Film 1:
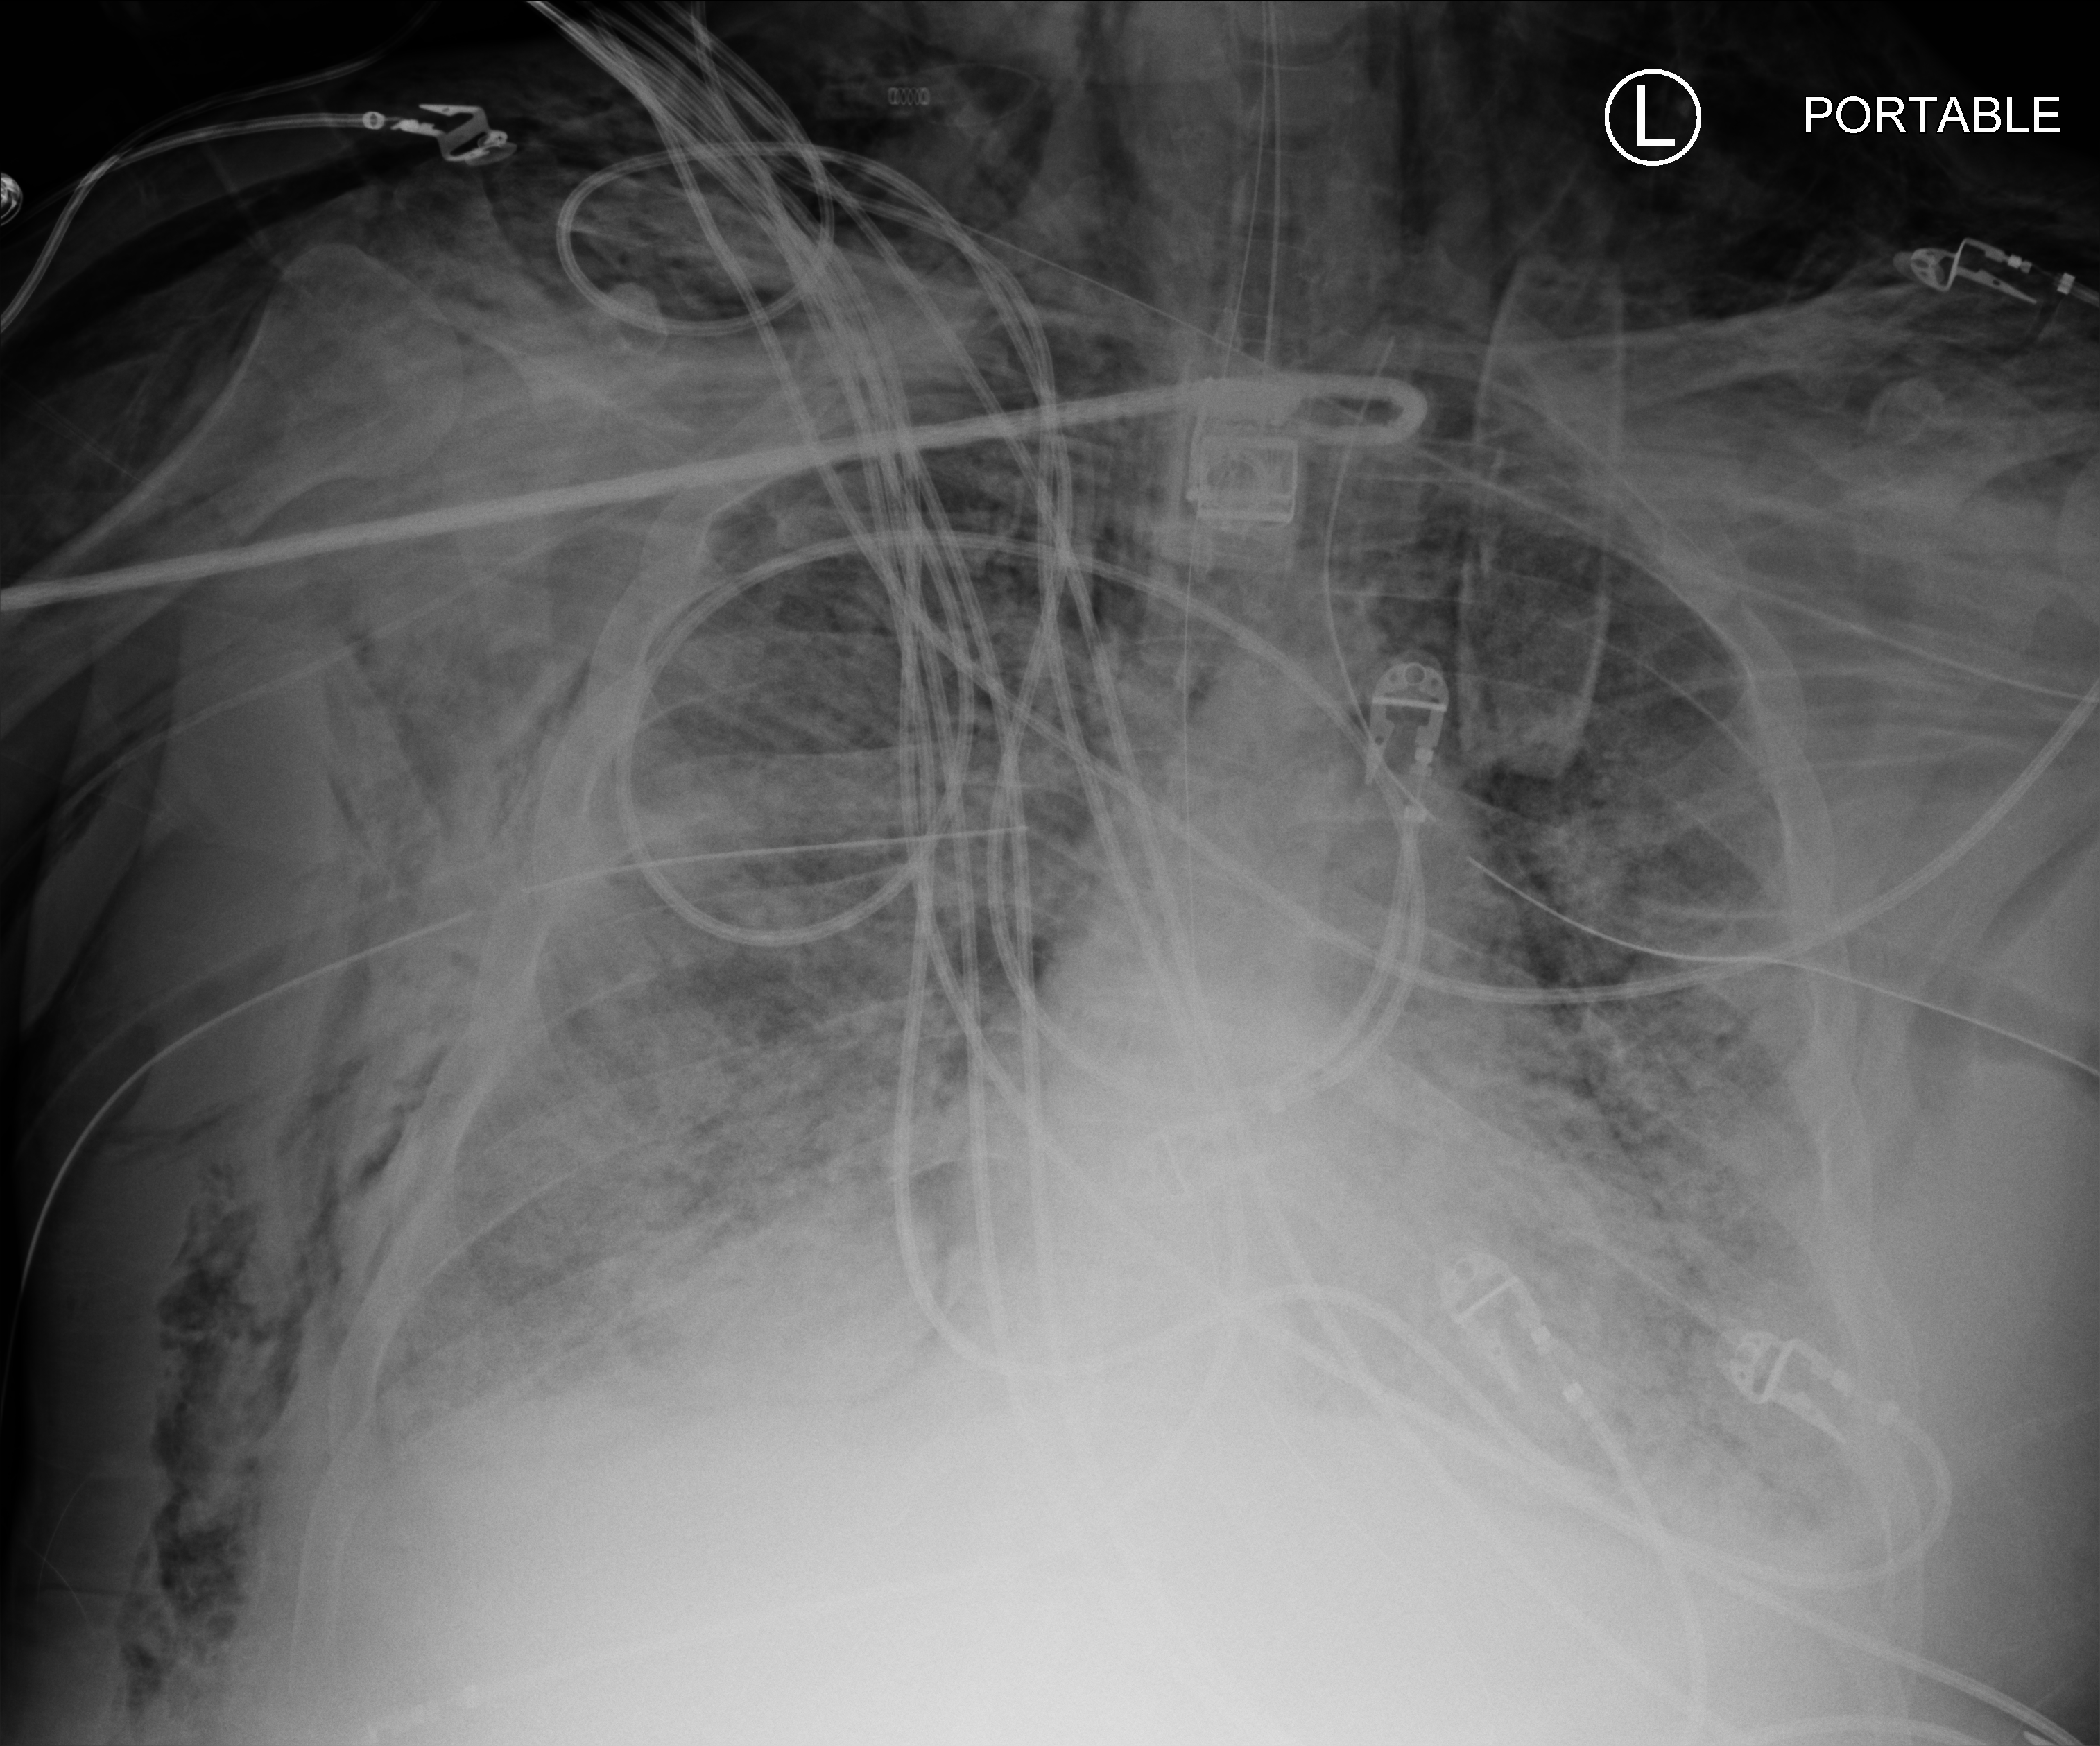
Chest X-ray, frontal view.
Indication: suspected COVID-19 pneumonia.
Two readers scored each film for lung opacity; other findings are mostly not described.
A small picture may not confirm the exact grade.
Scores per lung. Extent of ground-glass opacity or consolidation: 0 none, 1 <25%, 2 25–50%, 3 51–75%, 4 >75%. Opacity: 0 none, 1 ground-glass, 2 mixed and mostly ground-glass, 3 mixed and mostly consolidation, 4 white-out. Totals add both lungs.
Reader 1: extent right 4, left 4 (total 8); opacity right 3, left 3 (total 6).
Reader 2: extent right 4, left 3 (total 7); opacity right 3, left 3 (total 6).
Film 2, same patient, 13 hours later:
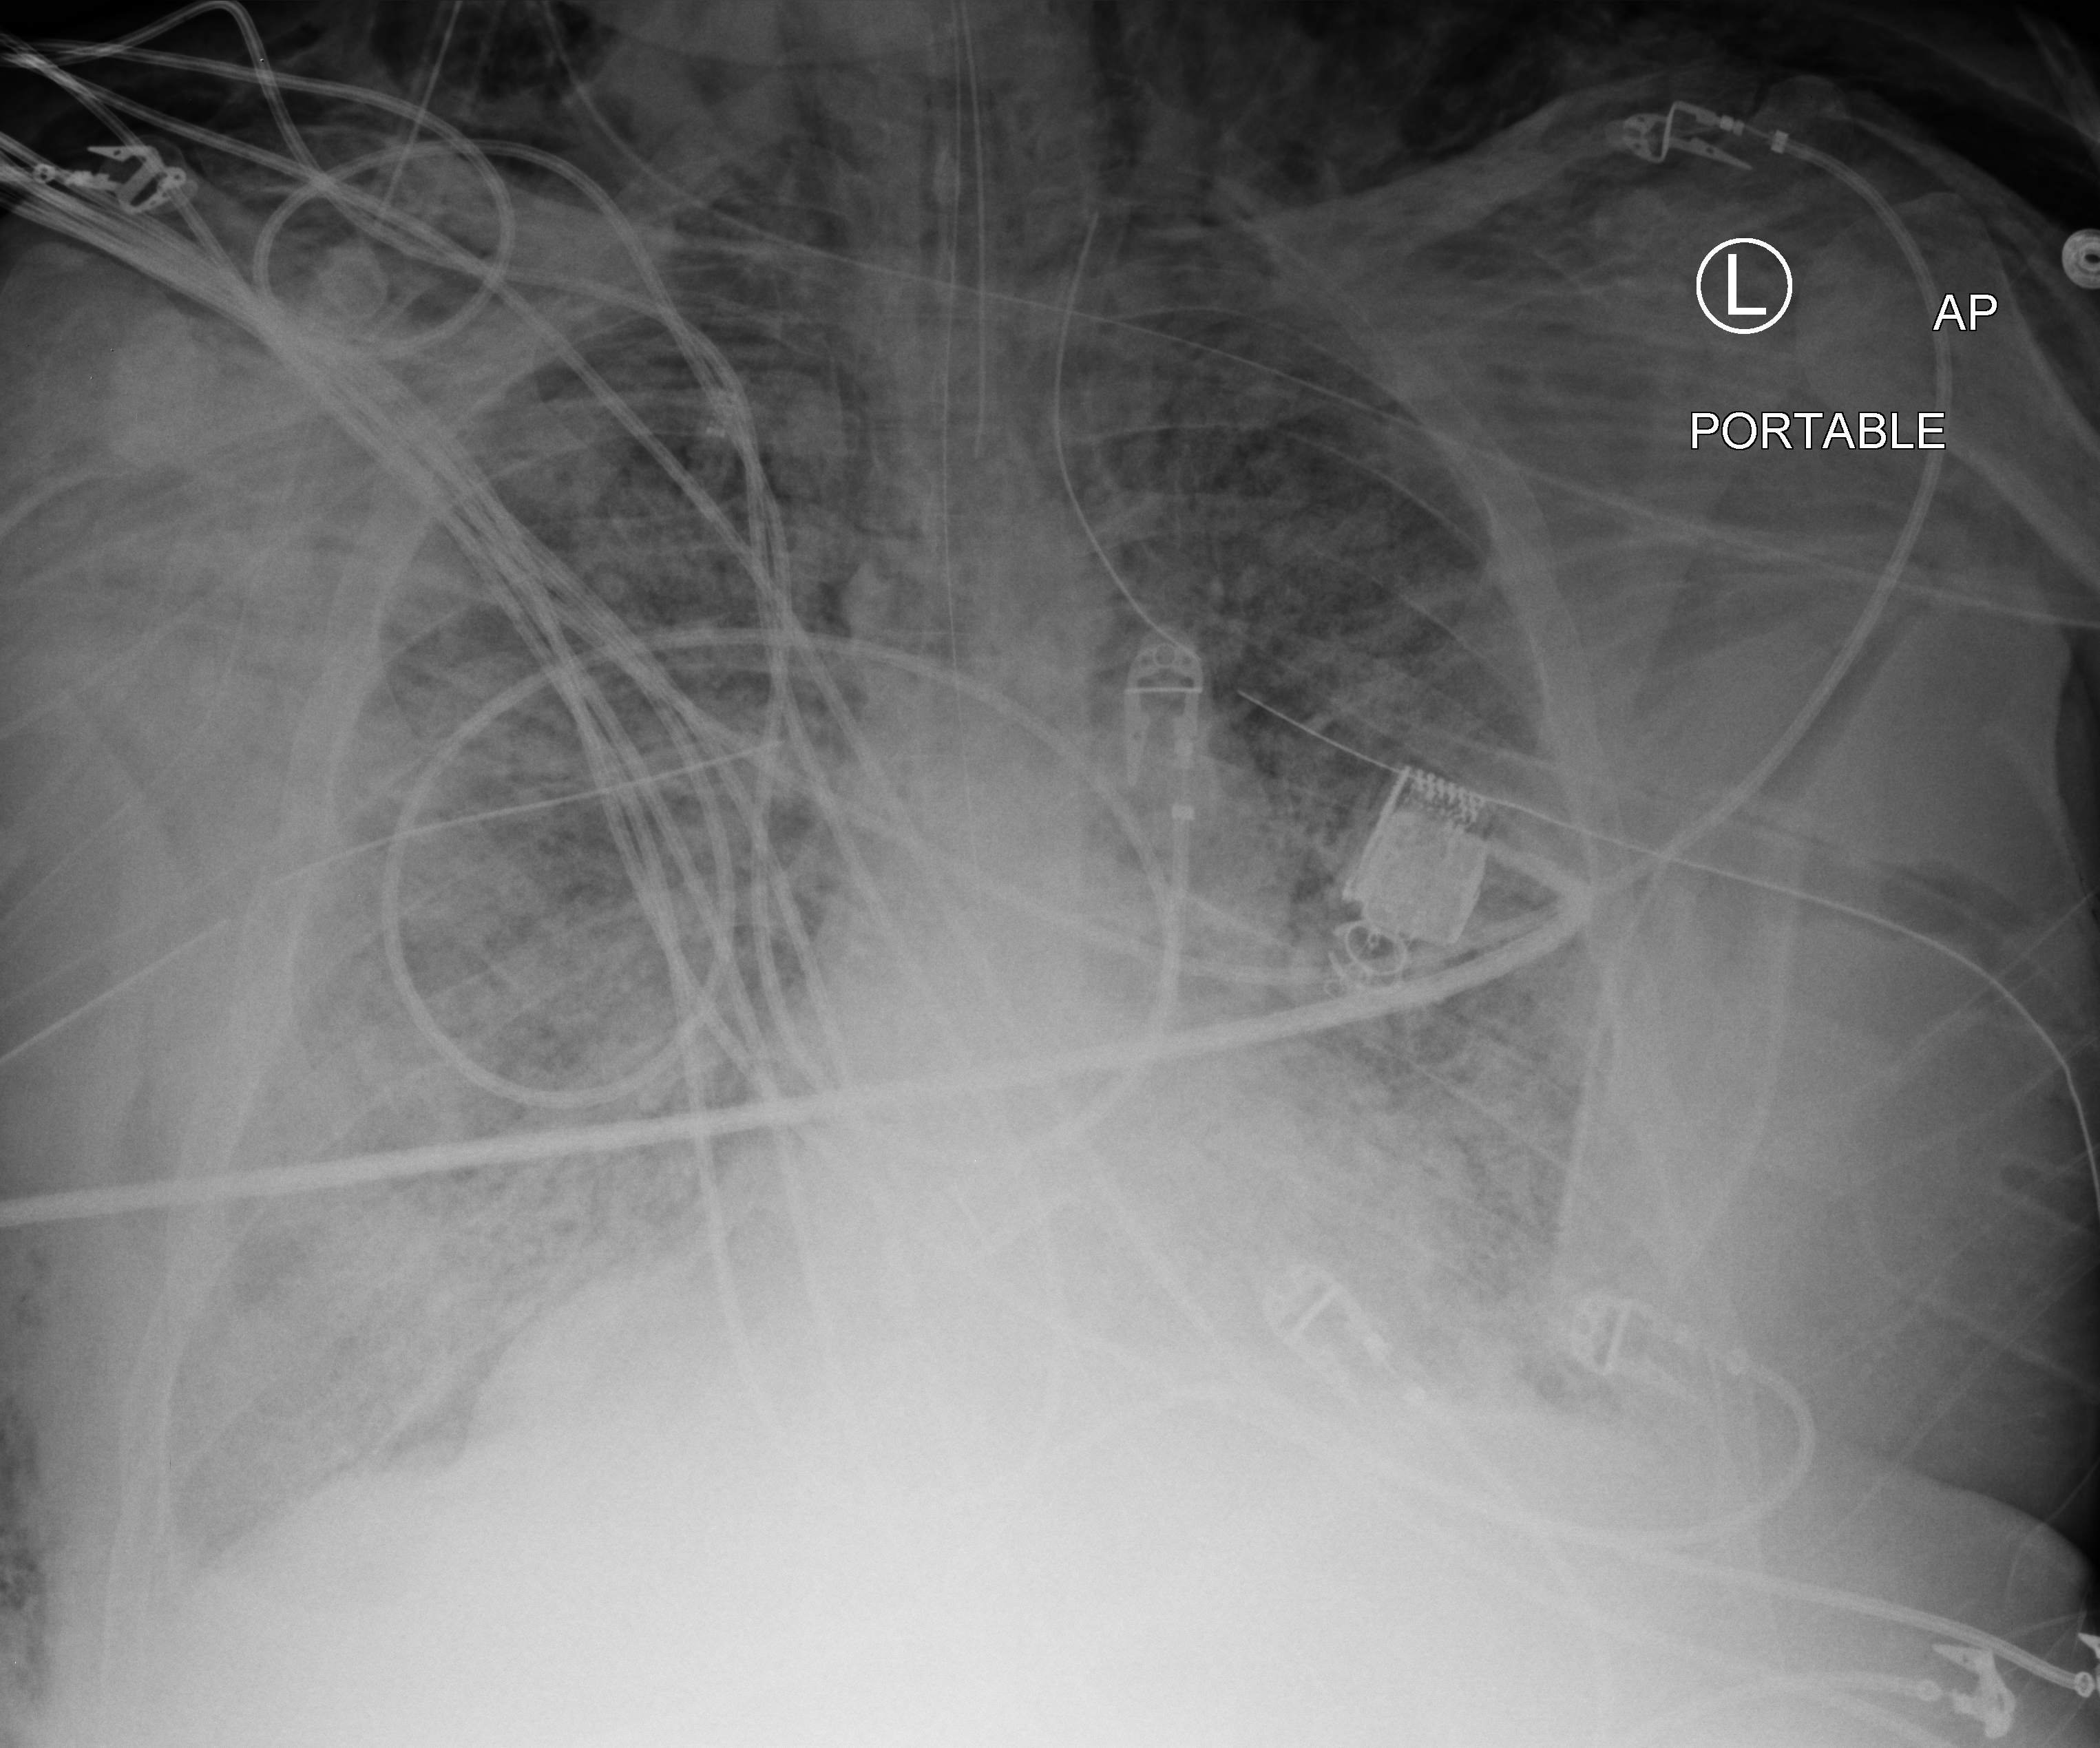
Reader 1: extent right 4, left 4 (total 8); opacity right 3, left 3 (total 6).
Reader 2: extent right 4, left 4 (total 8); opacity right 3, left 3 (total 6).
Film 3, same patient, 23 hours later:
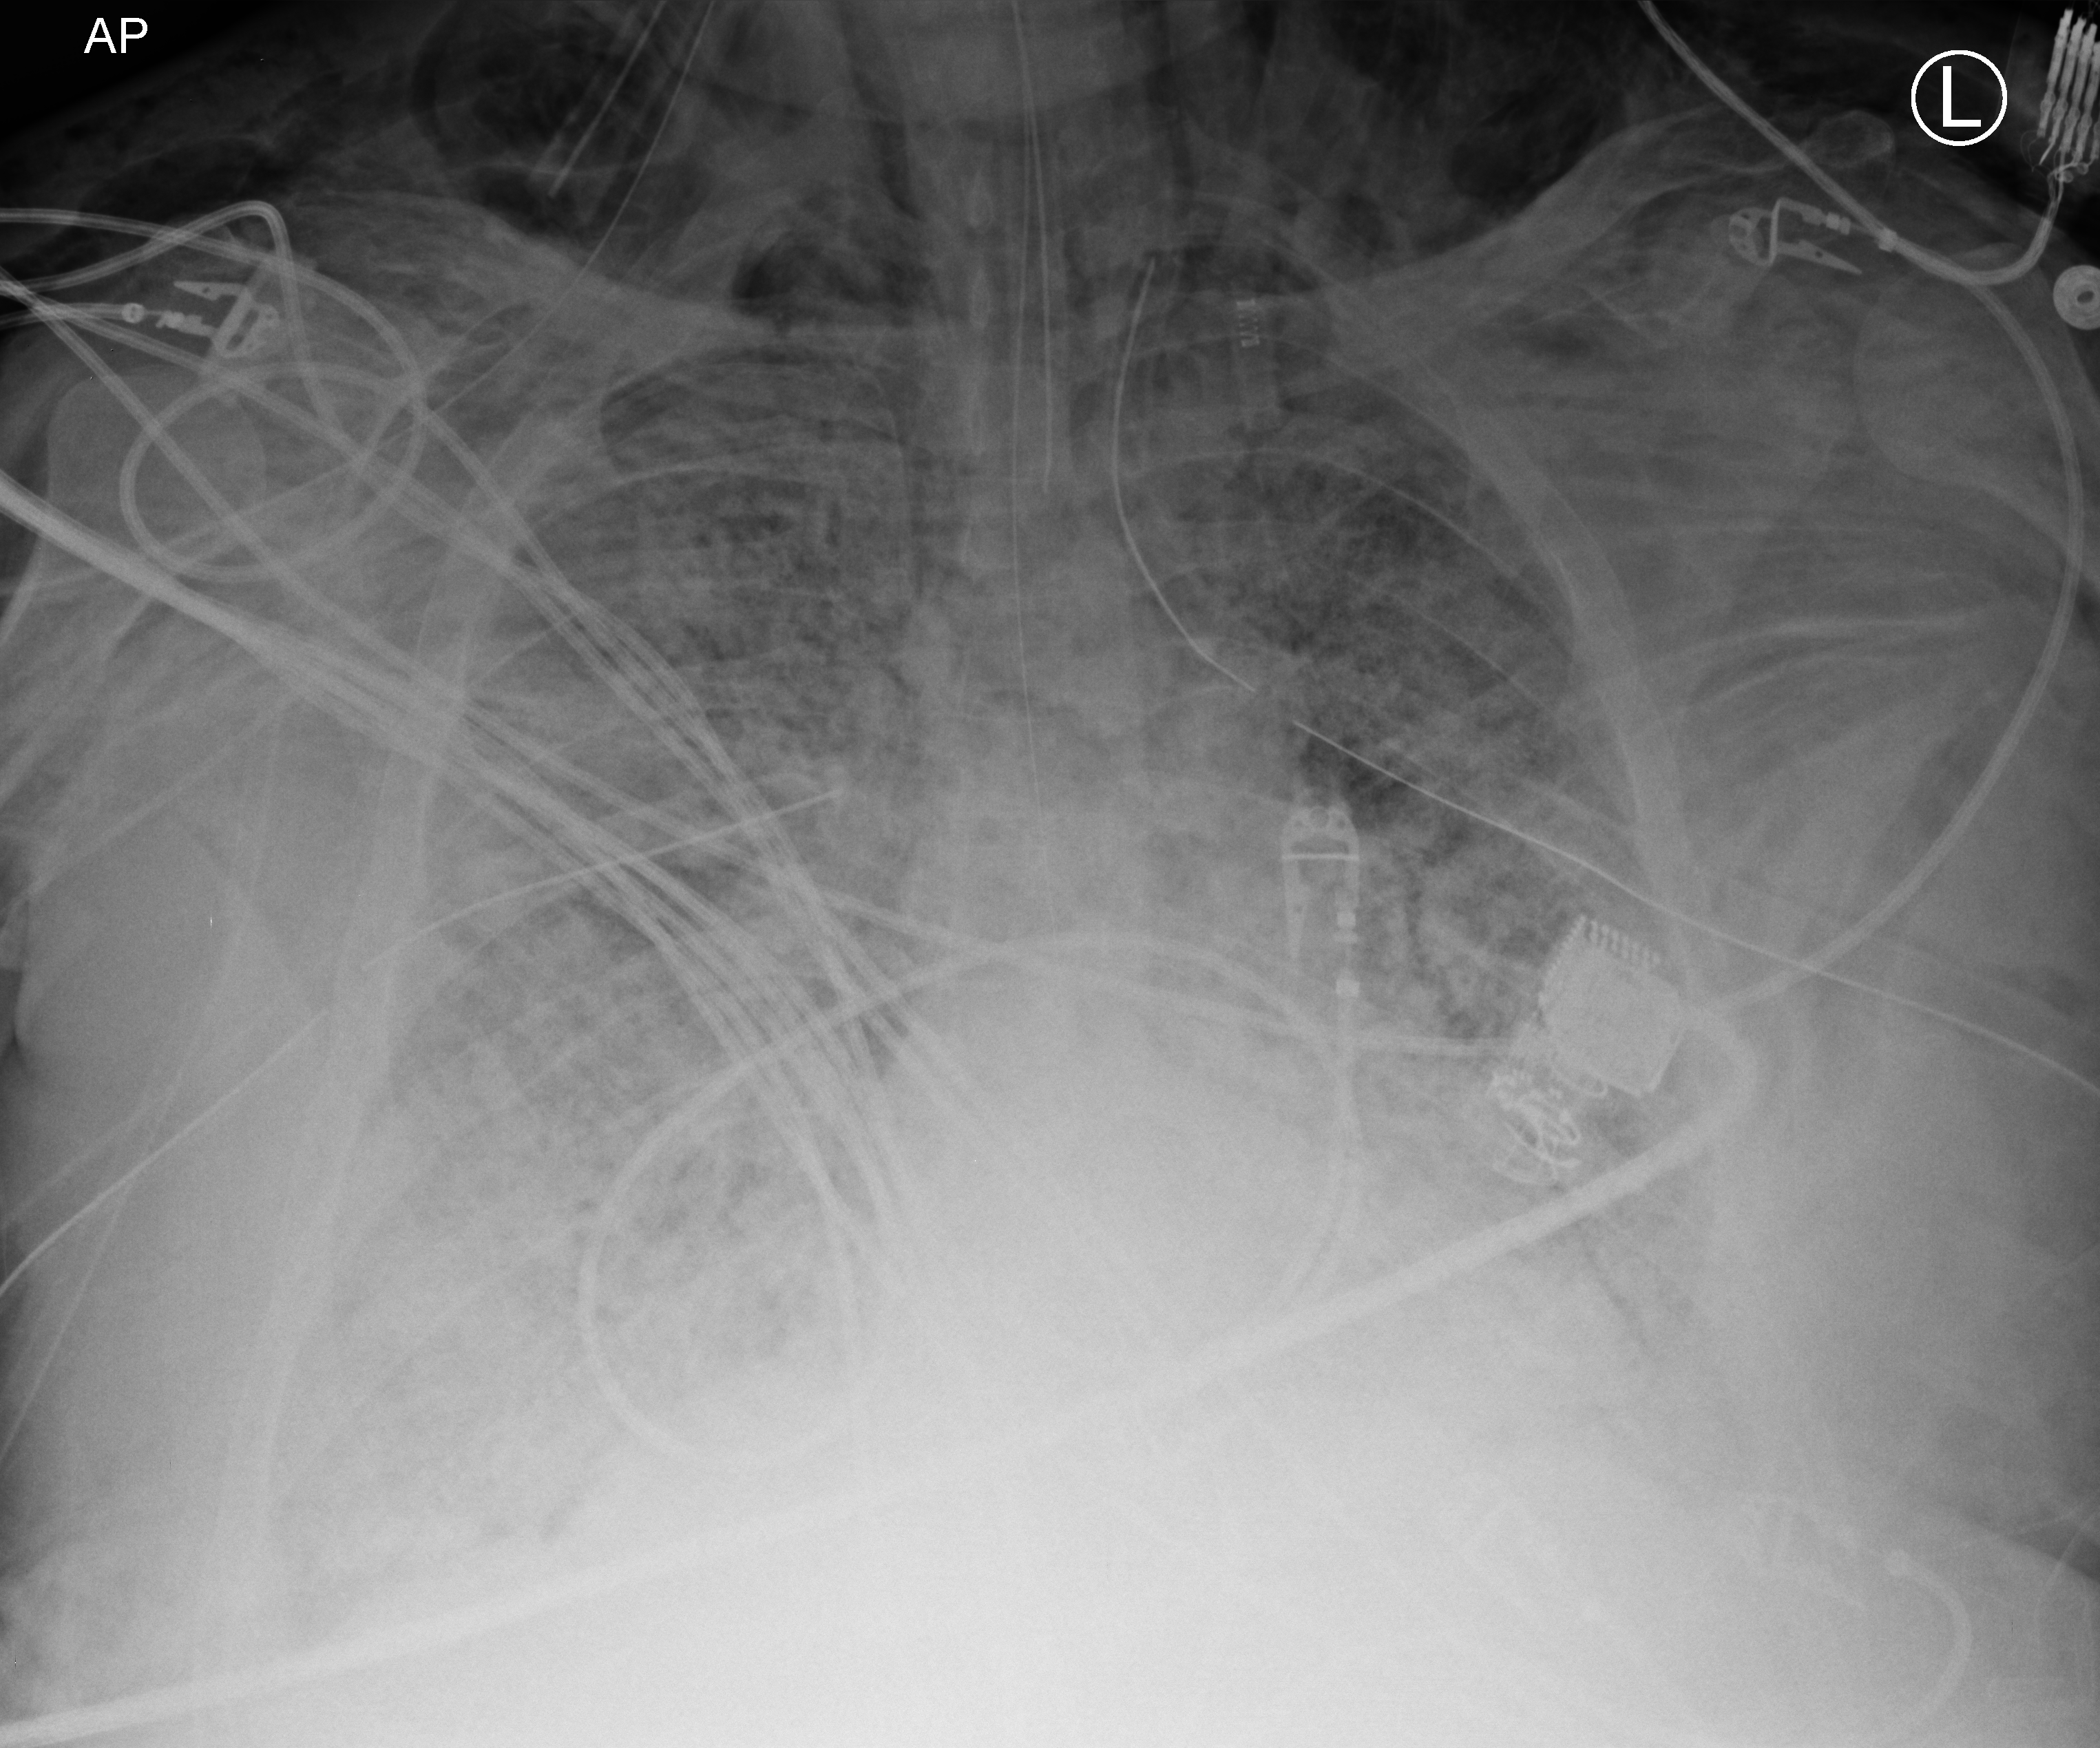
Reader 1: extent right 4, left 4 (total 8); opacity right 3, left 3 (total 6).
Reader 2: extent right 4, left 4 (total 8); opacity right 3, left 3 (total 6).
Mean total extent rose from 7.5 of 8 on the first film to 8 on the last.